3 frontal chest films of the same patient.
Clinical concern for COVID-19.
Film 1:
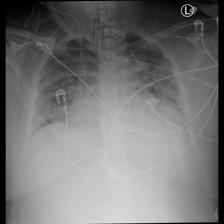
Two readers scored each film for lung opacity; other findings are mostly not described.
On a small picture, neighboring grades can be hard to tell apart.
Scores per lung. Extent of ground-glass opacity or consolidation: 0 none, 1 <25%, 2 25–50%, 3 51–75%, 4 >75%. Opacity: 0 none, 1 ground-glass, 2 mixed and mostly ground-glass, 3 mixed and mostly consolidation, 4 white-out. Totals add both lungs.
Reader 1: extent right 4, left 4 (total 8); opacity right 2, left 2 (total 4).
Reader 2: extent right 3, left 3 (total 6); opacity right 1, left 2 (total 3).
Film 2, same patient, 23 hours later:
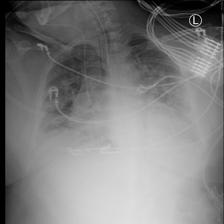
Reader 1: extent right 3, left 3 (total 6); opacity right 2, left 2 (total 4).
Reader 2: extent right 2, left 3 (total 5); opacity right 2, left 2 (total 4).
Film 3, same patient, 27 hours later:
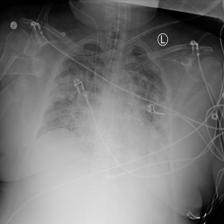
Reader 1: extent right 4, left 4 (total 8); opacity right 3, left 3 (total 6).
Reader 2: extent right 4, left 4 (total 8); opacity right 3, left 3 (total 6).
From the first film to the last, mean total extent rose from 7 to 8 of 8.